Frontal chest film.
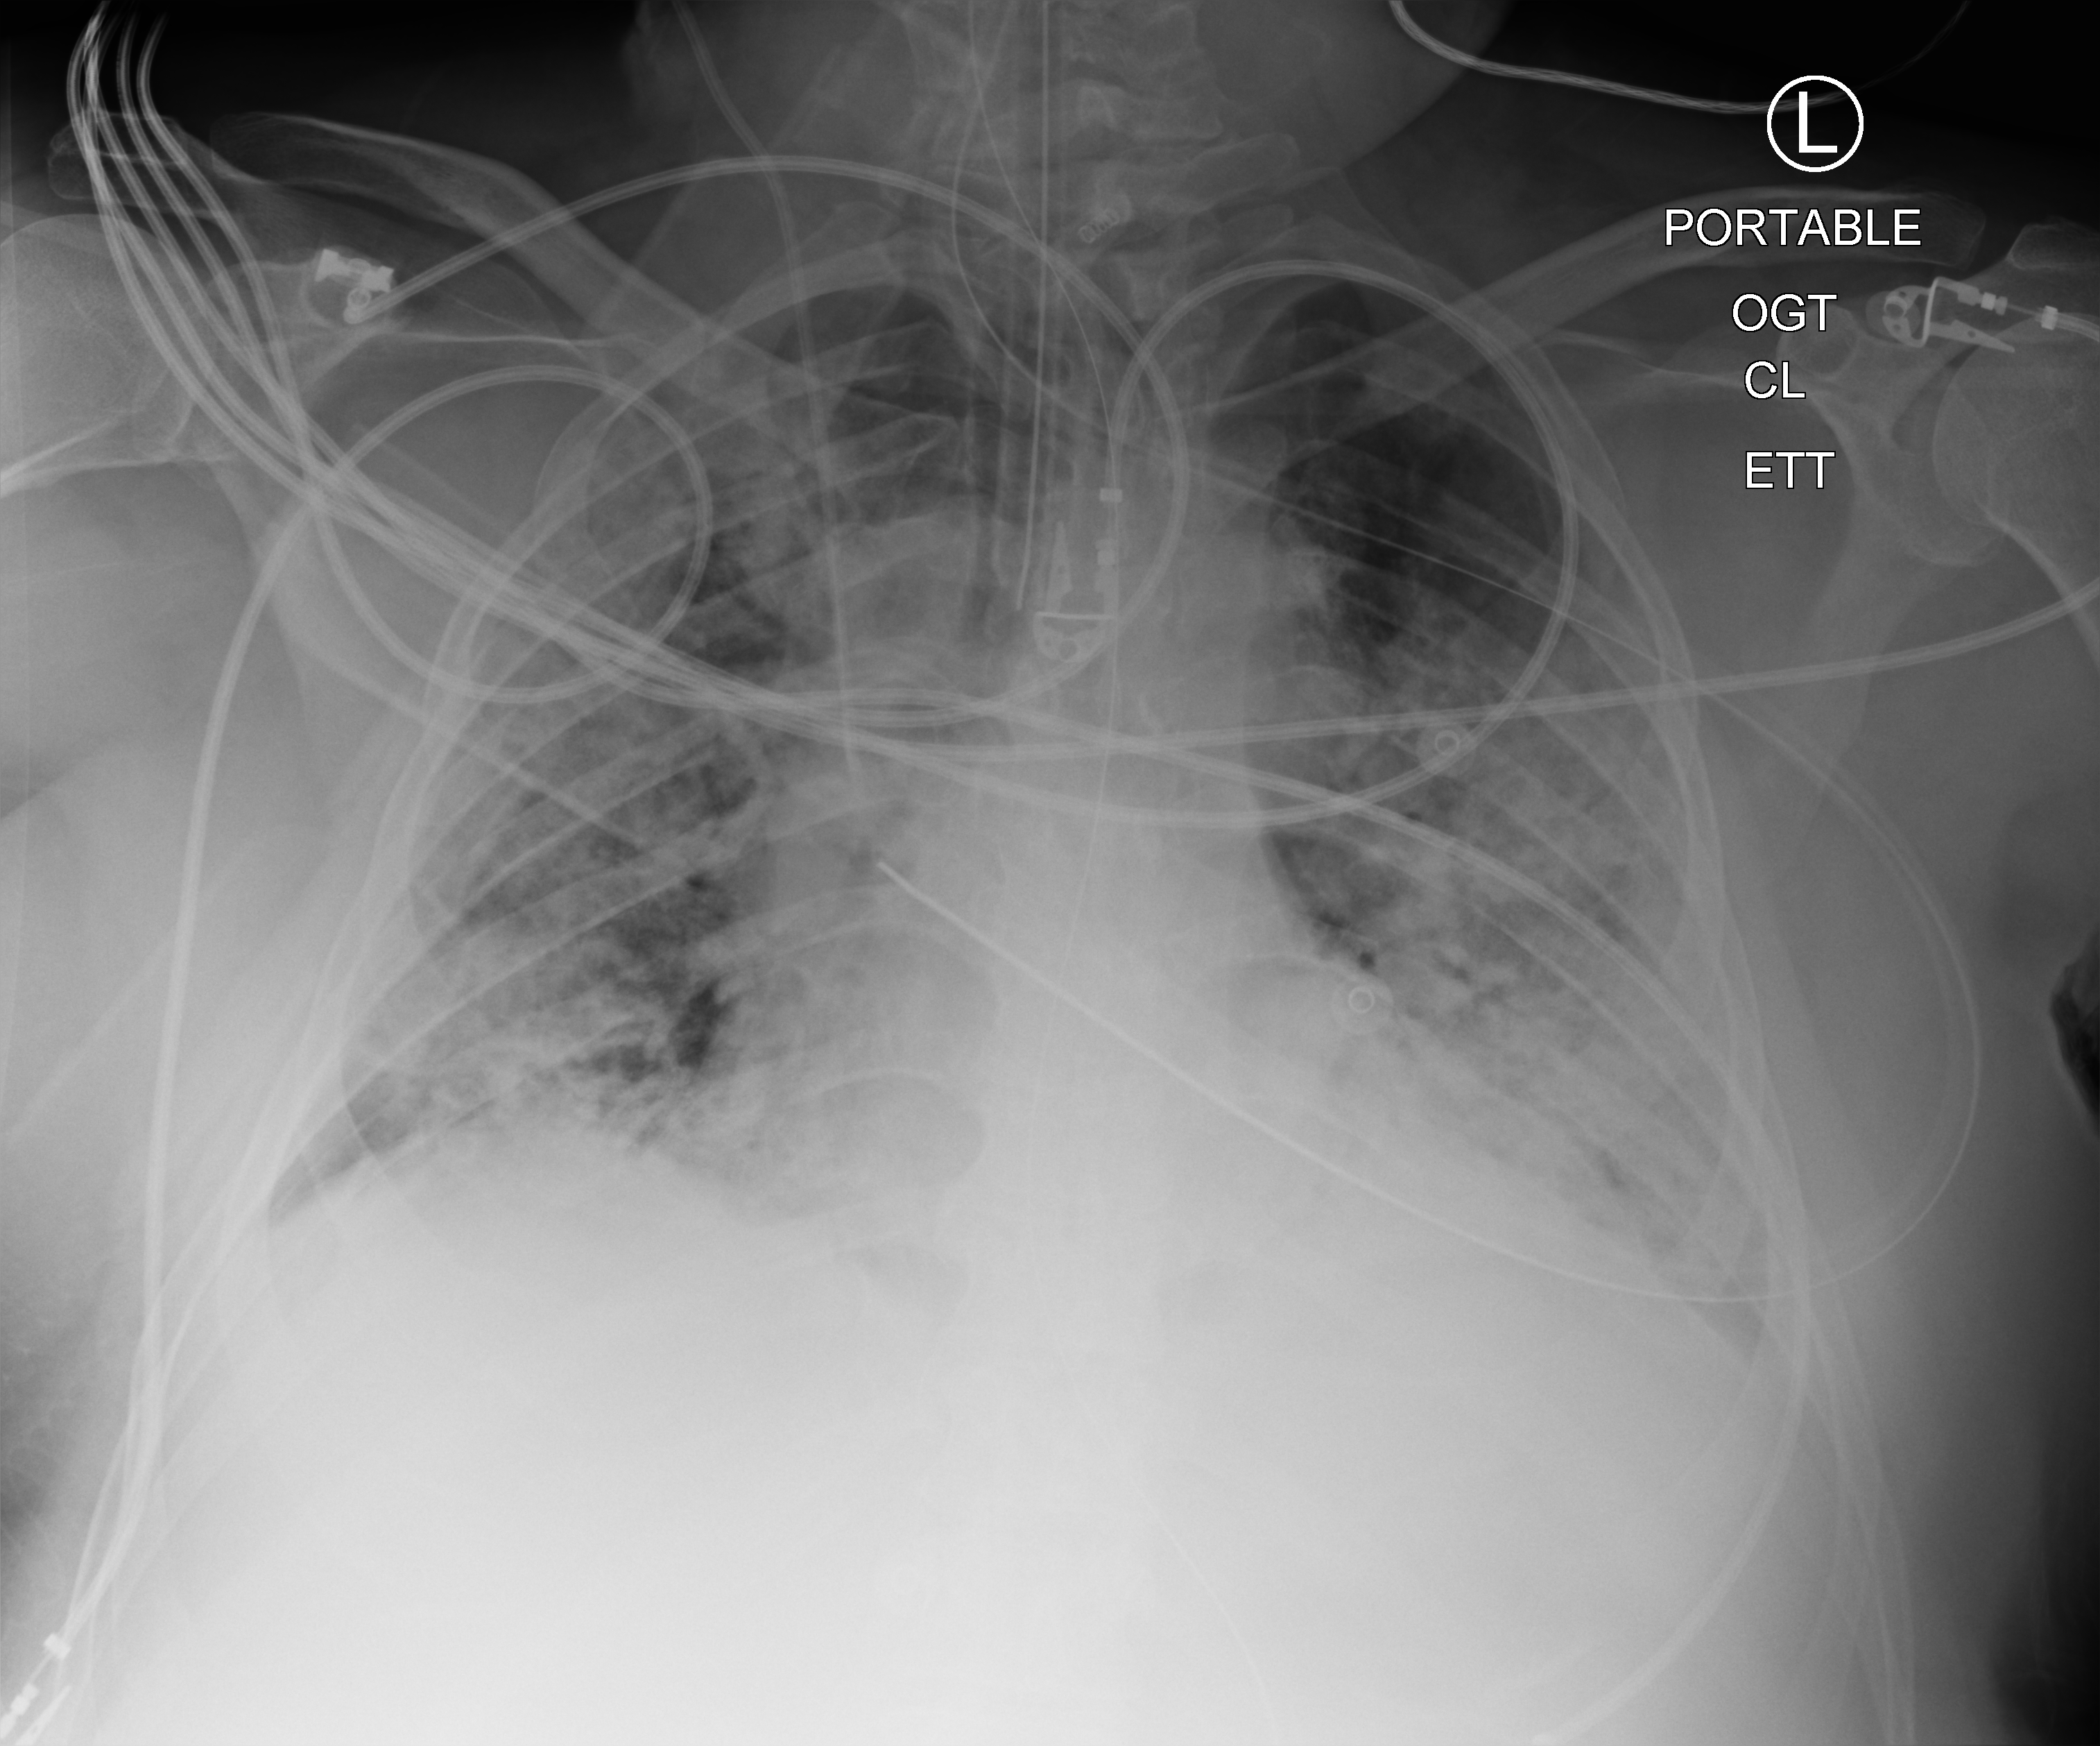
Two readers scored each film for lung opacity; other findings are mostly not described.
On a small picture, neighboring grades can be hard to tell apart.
Right lung: one reader saw mixed opacity, mostly ground-glass, involving over 75%; the other saw mixed opacity, mostly consolidation, involving over 75%. Left lung: mixed opacity, mostly ground-glass, involving 51–75%.